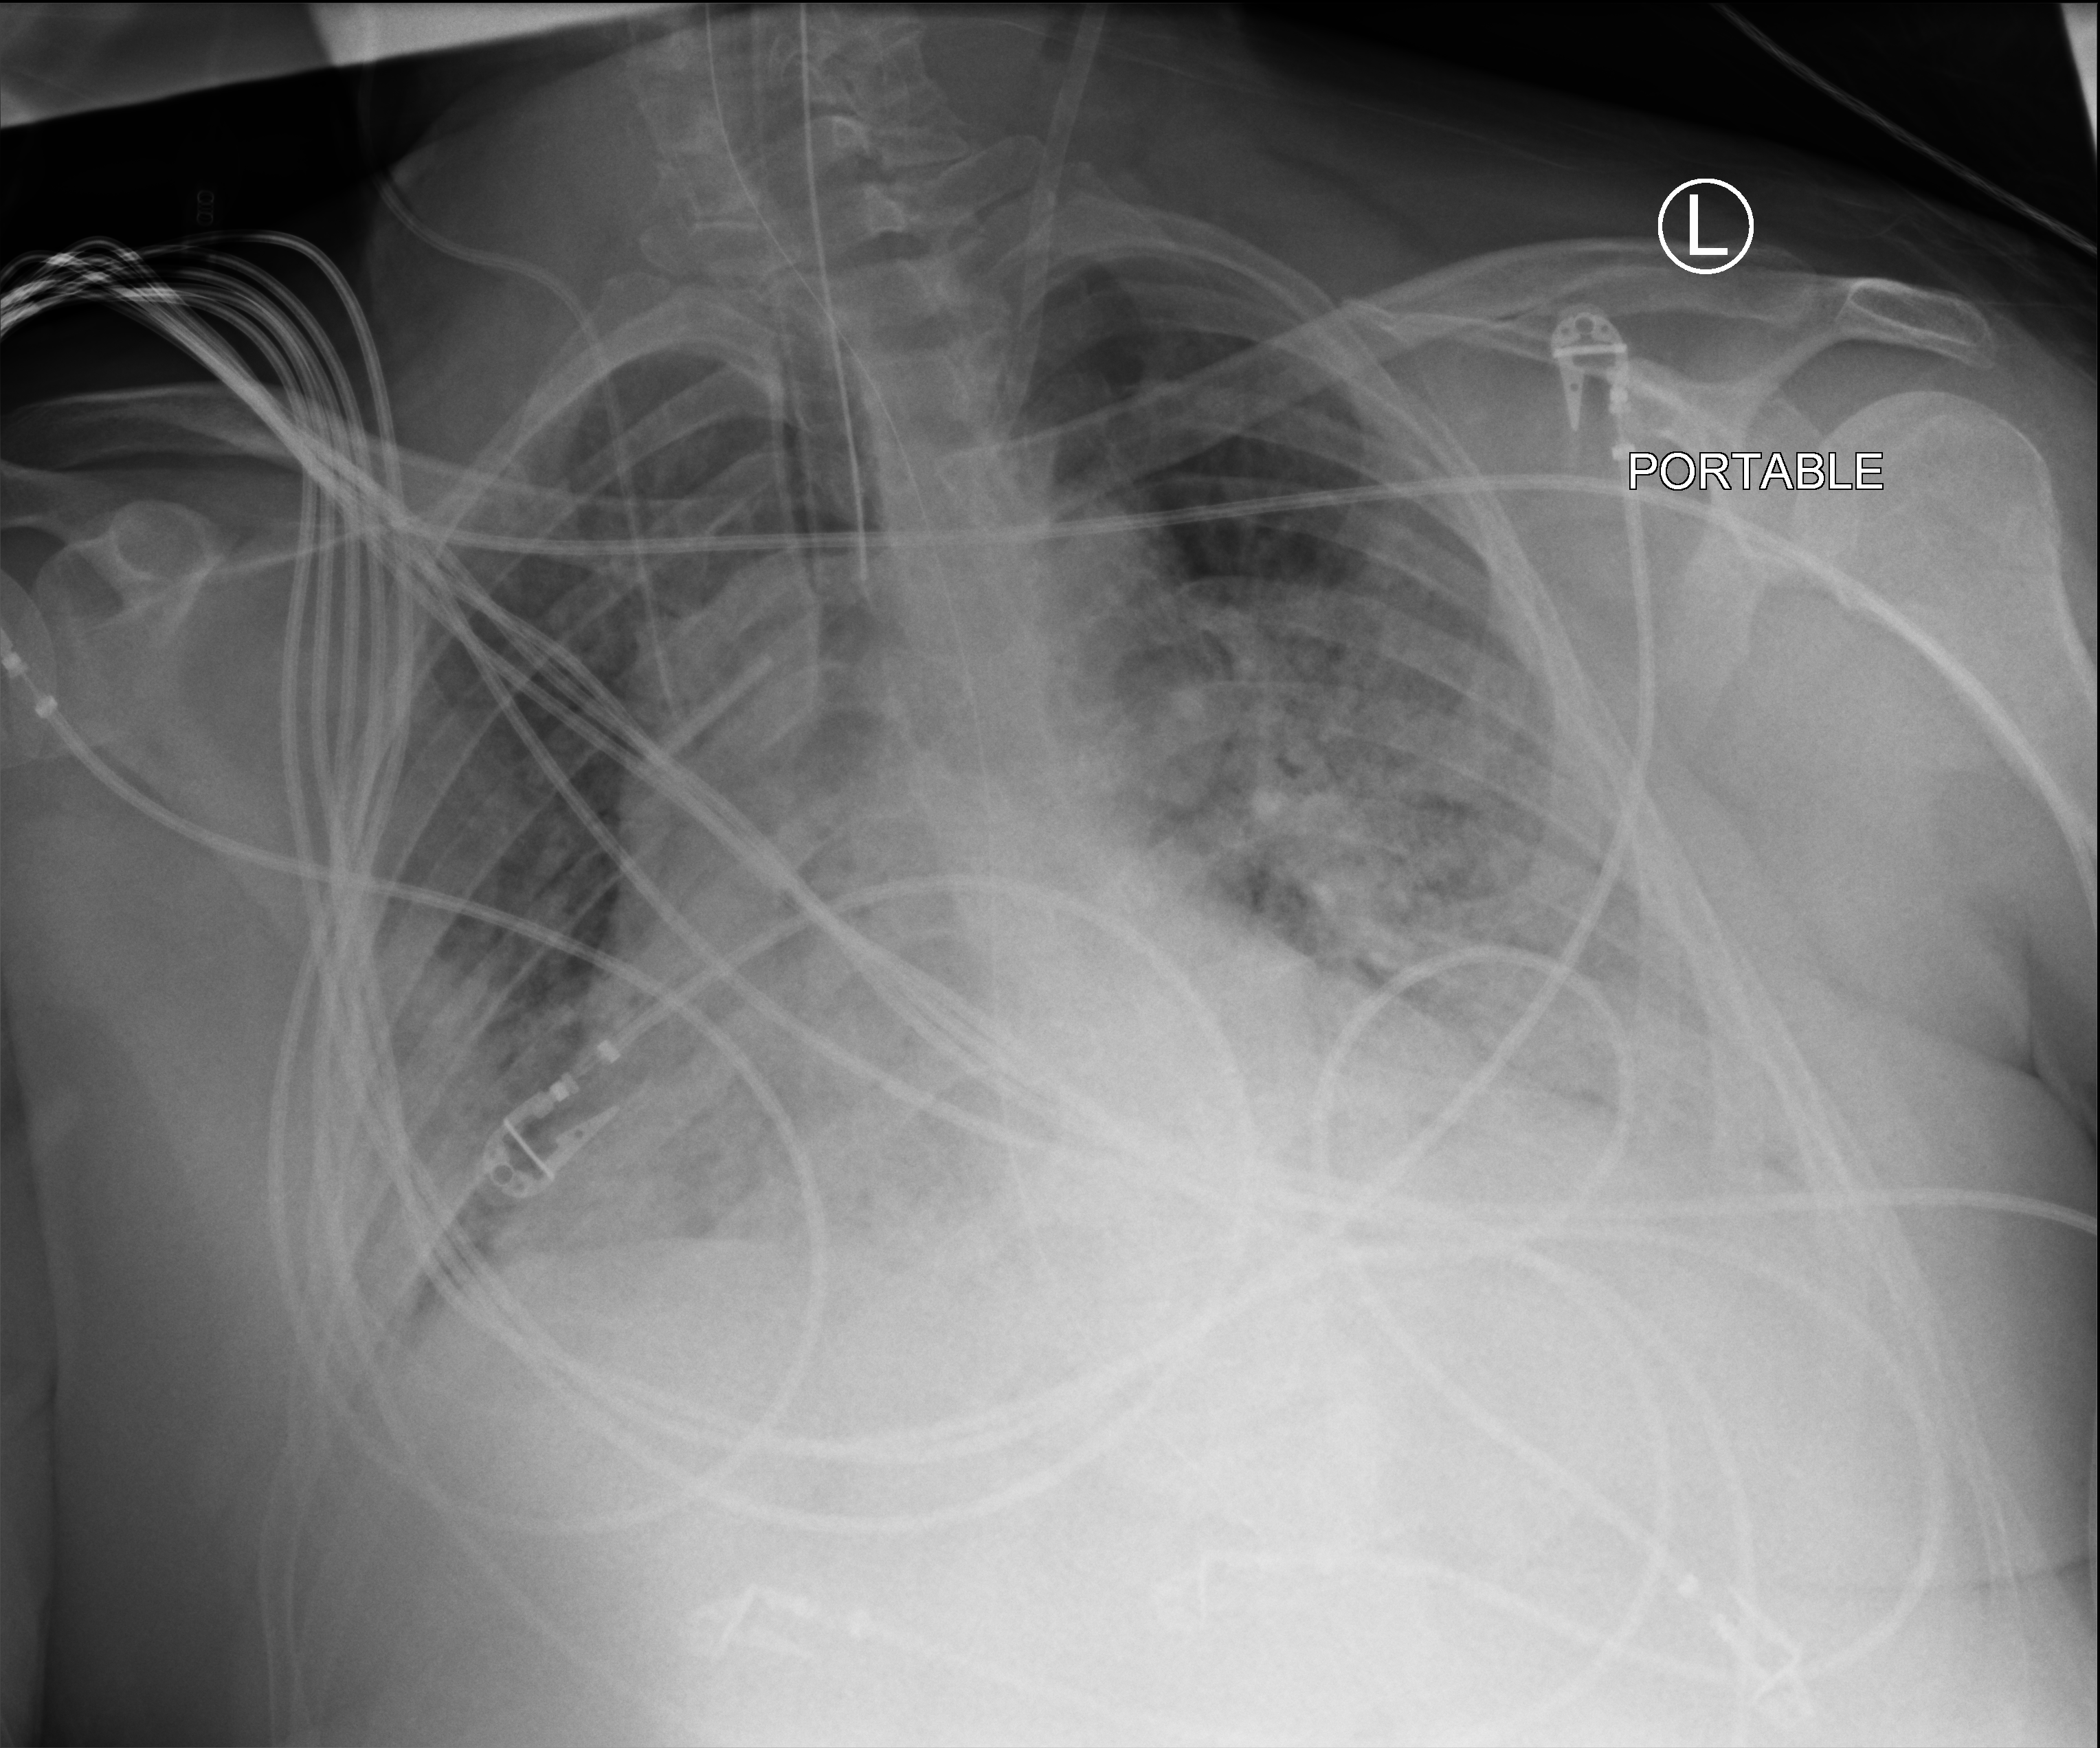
Chest X-ray, frontal view.
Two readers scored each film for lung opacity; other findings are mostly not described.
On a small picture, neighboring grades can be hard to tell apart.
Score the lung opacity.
Right lung: one reader saw ground-glass opacity, involving 25–50%; the other saw mixed opacity, mostly ground-glass, involving 25–50%. Left lung: mixed opacity, mostly ground-glass, involving 51–75%.